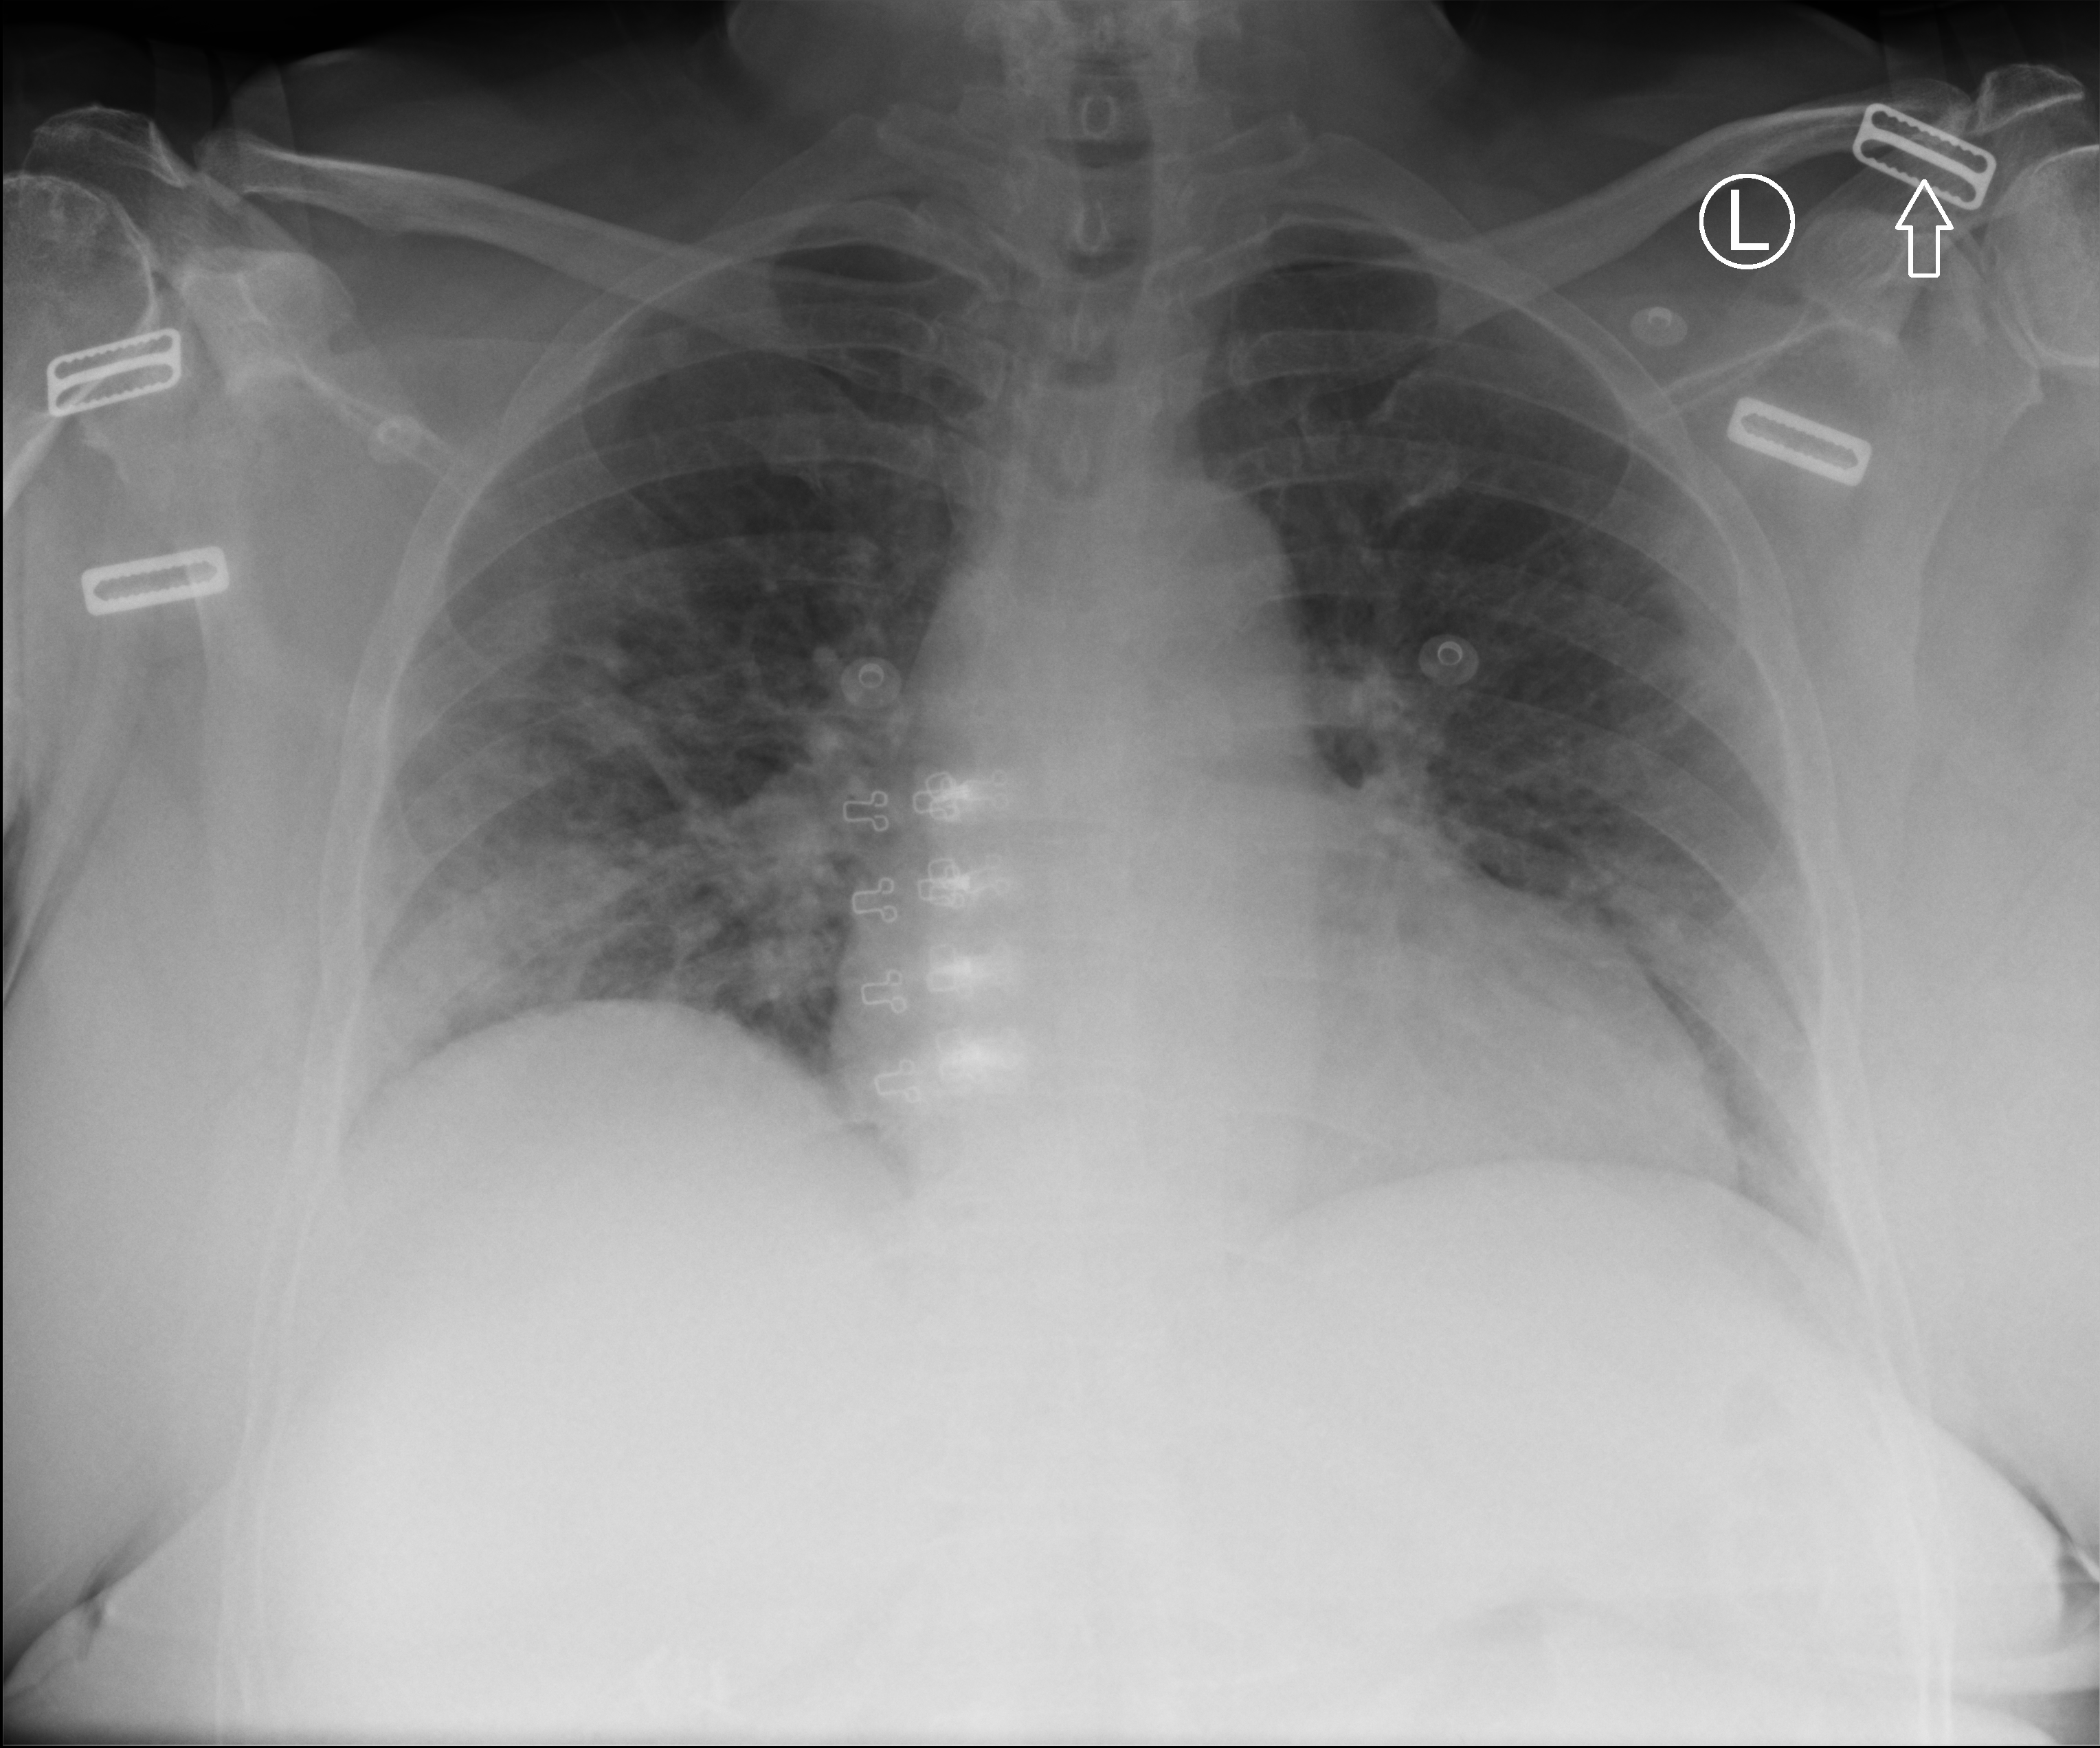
Chest X-ray, frontal view.
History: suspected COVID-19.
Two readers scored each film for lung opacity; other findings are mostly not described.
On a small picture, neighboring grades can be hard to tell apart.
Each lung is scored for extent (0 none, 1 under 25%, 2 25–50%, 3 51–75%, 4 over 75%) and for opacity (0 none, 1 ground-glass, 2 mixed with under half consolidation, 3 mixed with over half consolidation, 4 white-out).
Reader 1: extent right 3, left 2 (total 5); opacity right 2, left 1 (total 3).
Reader 2: extent right 2, left 3 (total 5); opacity right 2, left 2 (total 4).